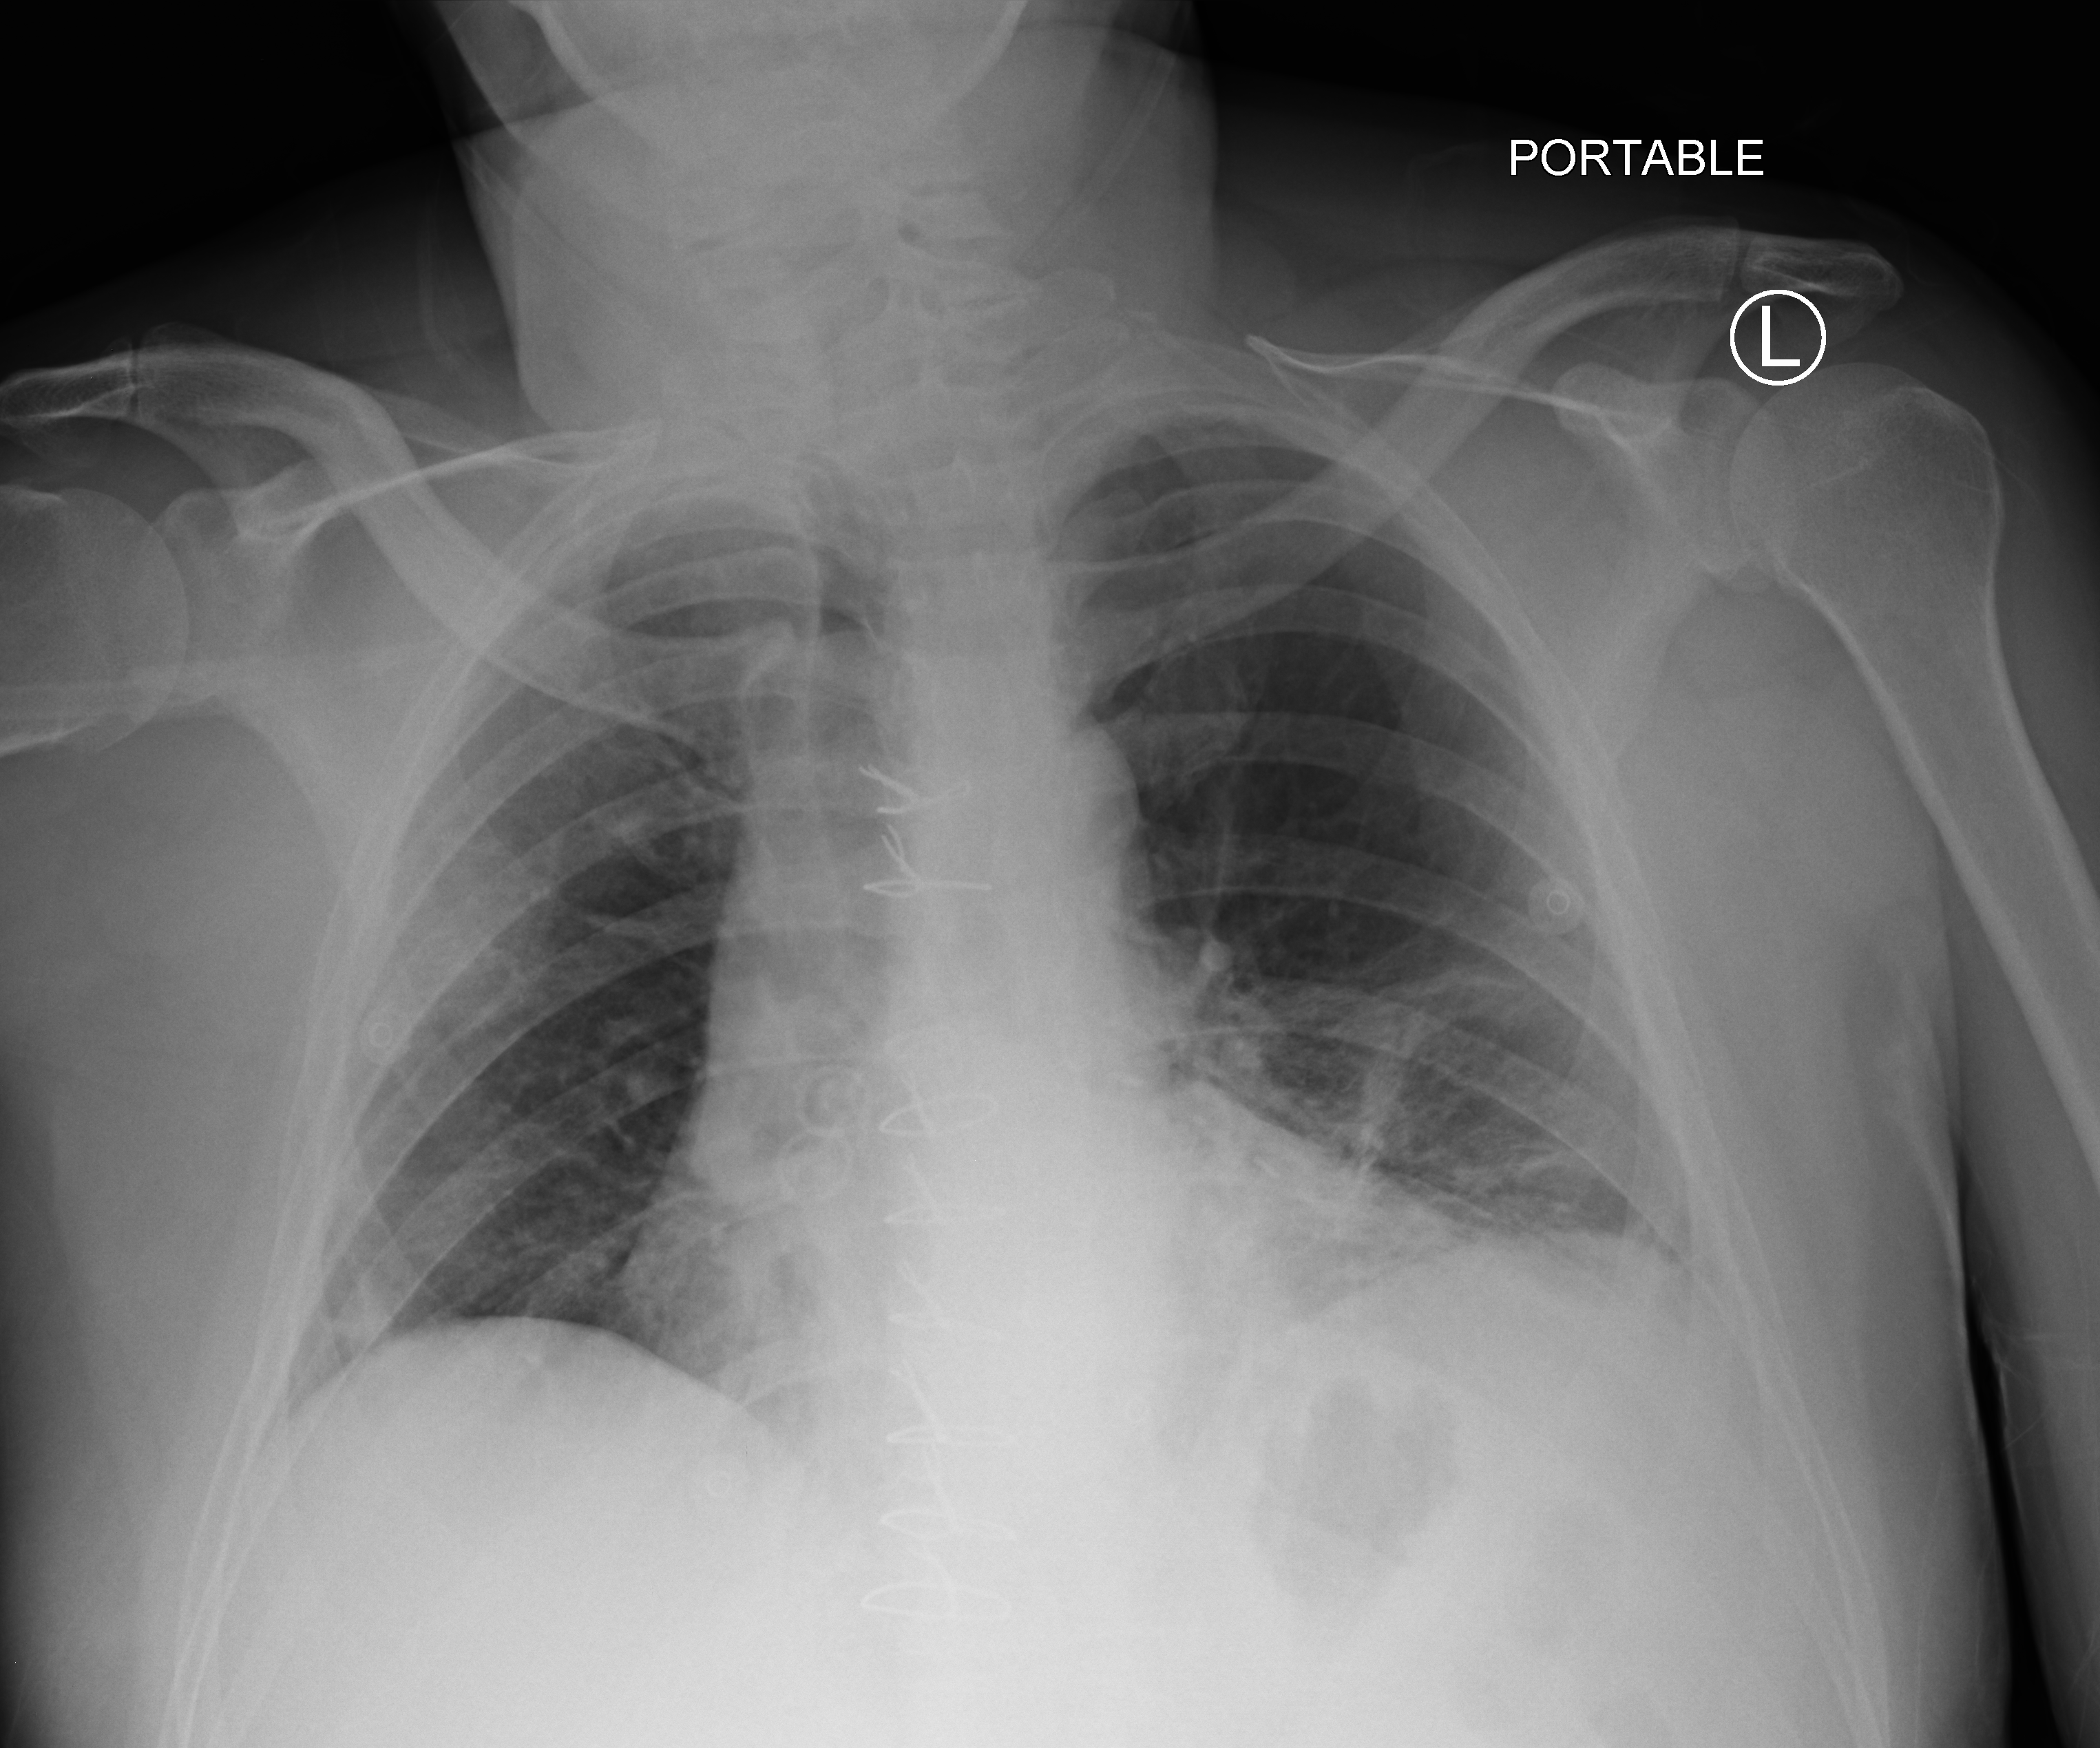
Frontal chest film.
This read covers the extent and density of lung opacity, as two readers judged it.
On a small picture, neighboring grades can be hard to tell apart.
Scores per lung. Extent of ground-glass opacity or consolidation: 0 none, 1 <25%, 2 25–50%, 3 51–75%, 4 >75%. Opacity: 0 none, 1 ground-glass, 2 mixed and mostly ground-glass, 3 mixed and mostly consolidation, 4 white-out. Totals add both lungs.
Reader 1: extent right 1, left 1 (total 2); opacity right 1, left 1 (total 2).
Reader 2: extent right 0, left 1 (total 1); opacity right 0, left 2 (total 2).